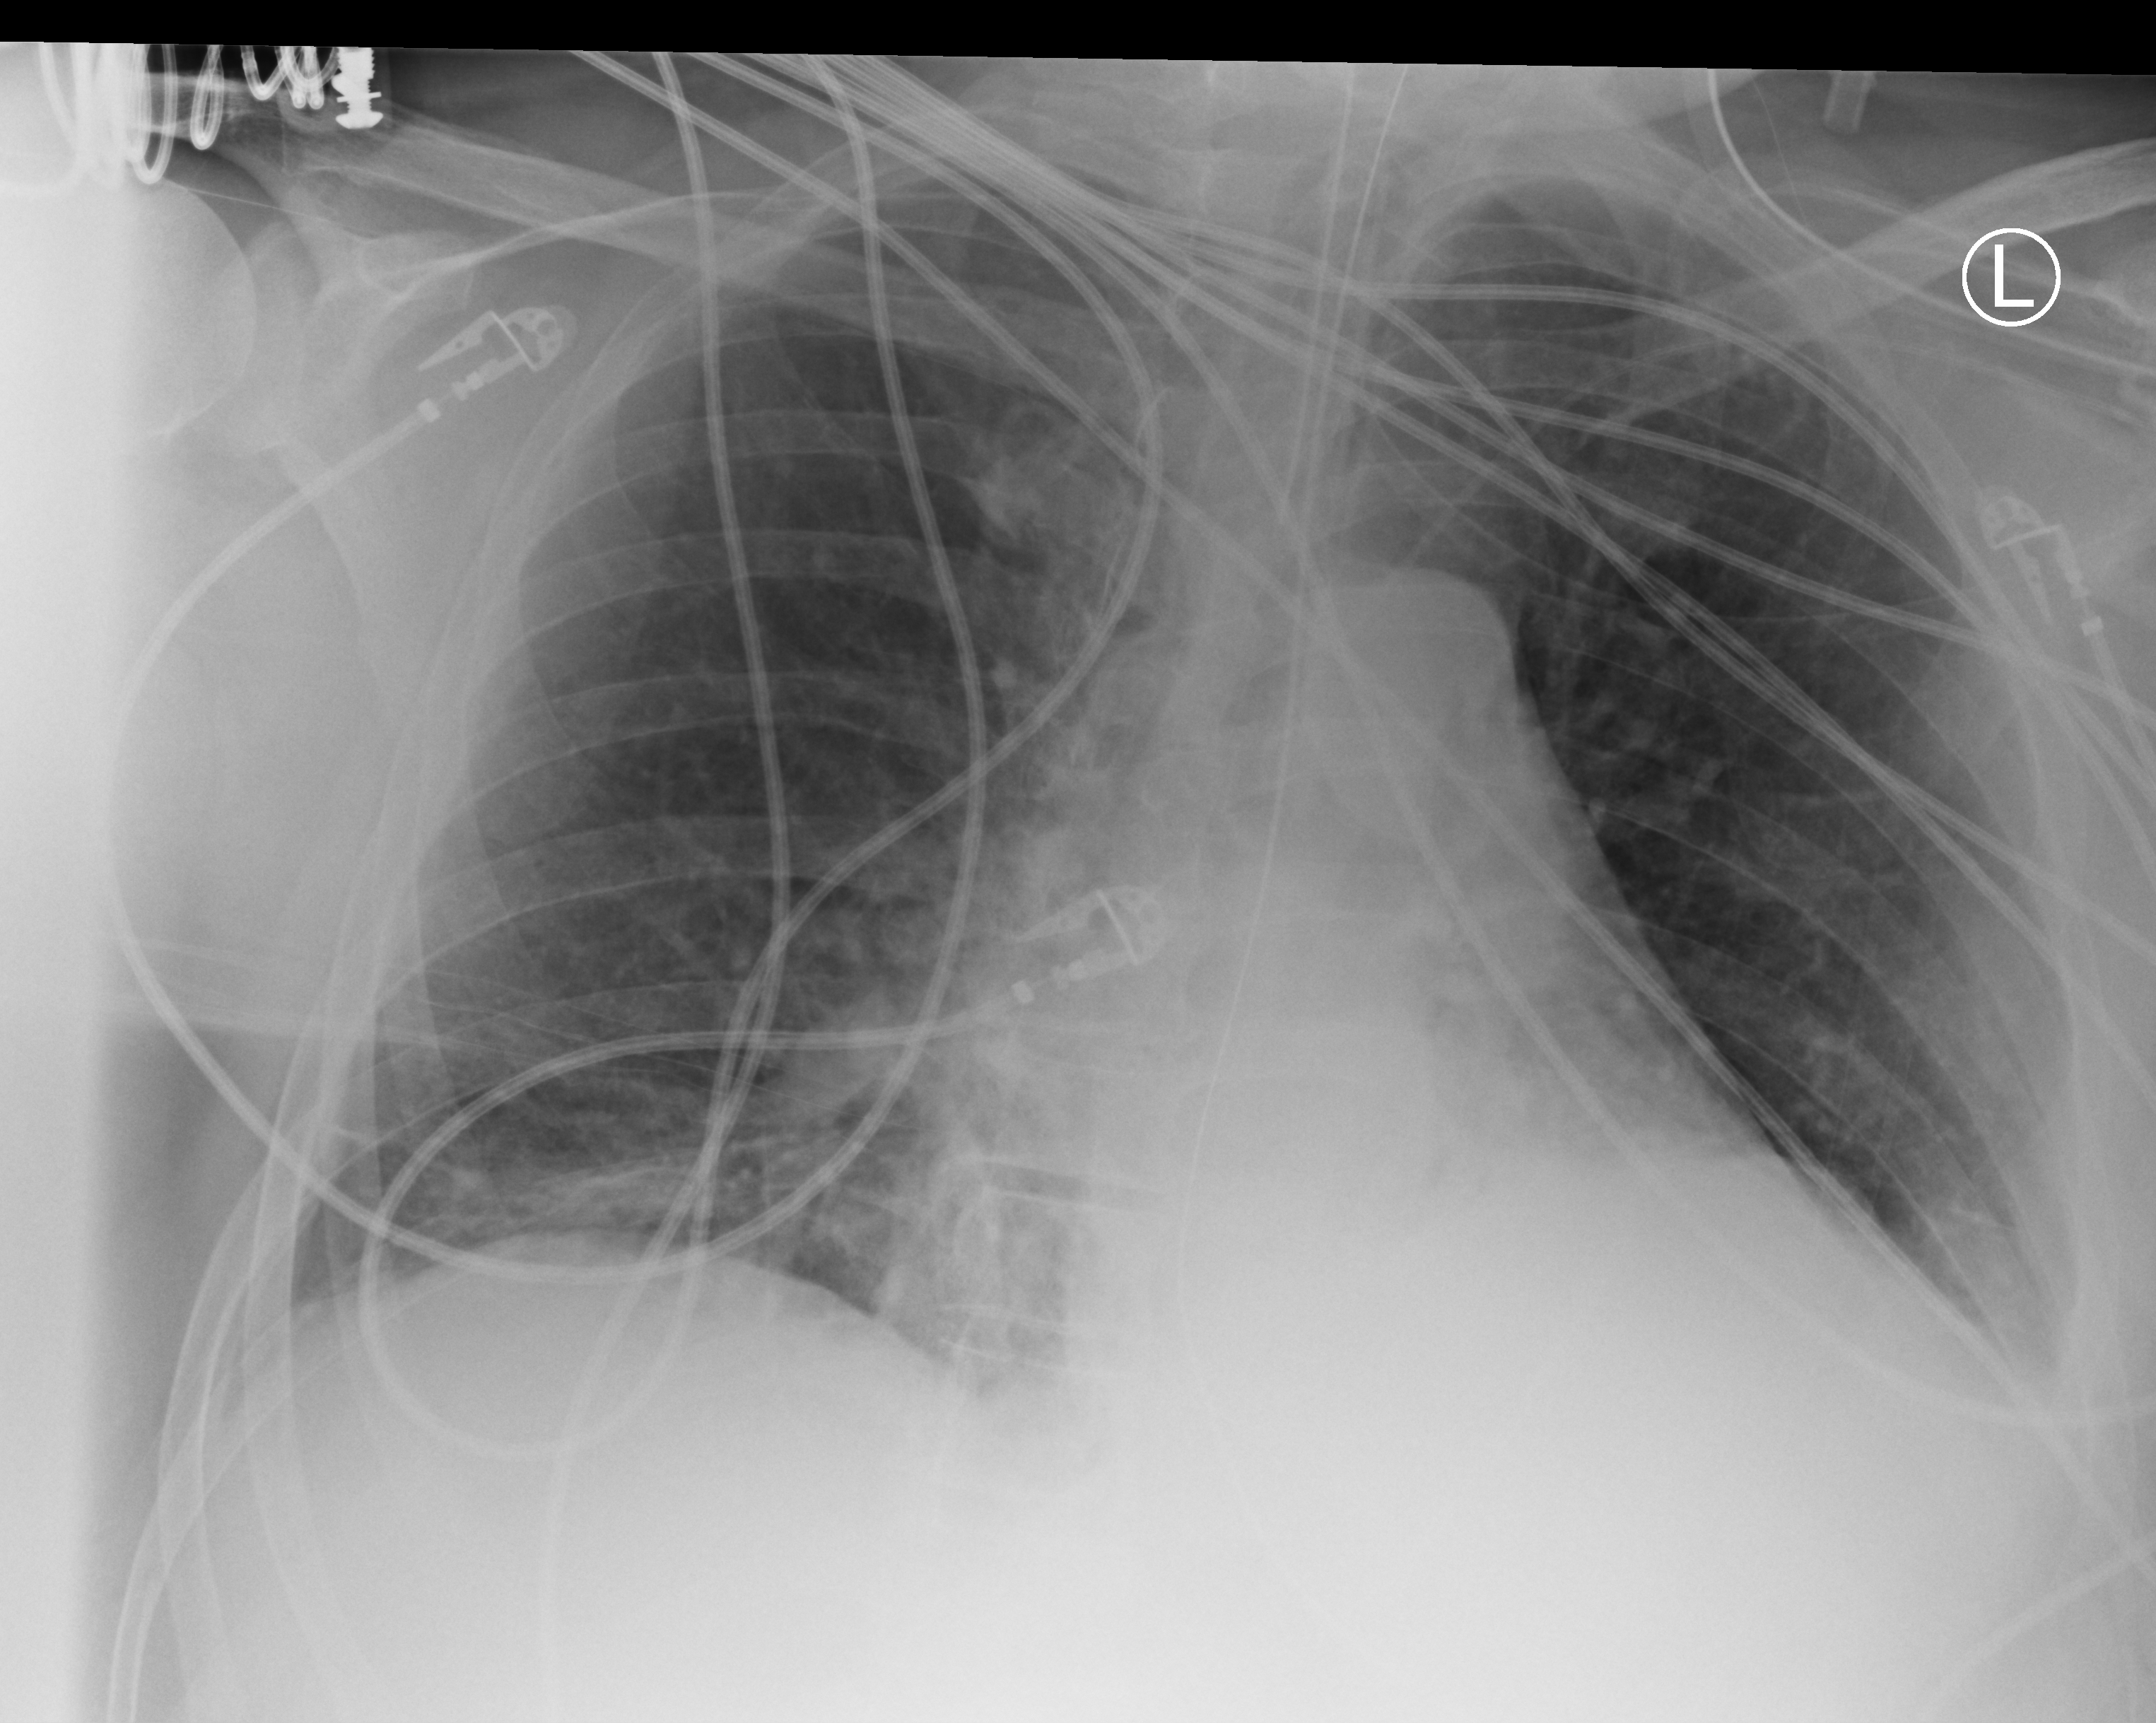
Chest X-ray, frontal view.
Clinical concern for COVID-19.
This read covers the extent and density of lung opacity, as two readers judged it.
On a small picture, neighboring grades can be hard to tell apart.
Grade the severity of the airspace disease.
Right lung: one reader saw ground-glass opacity, involving under 25%; the other saw mixed opacity, mostly ground-glass, involving under 25%. Left lung: one reader saw ground-glass opacity, involving under 25%; the other saw mixed opacity, mostly ground-glass, involving under 25%.